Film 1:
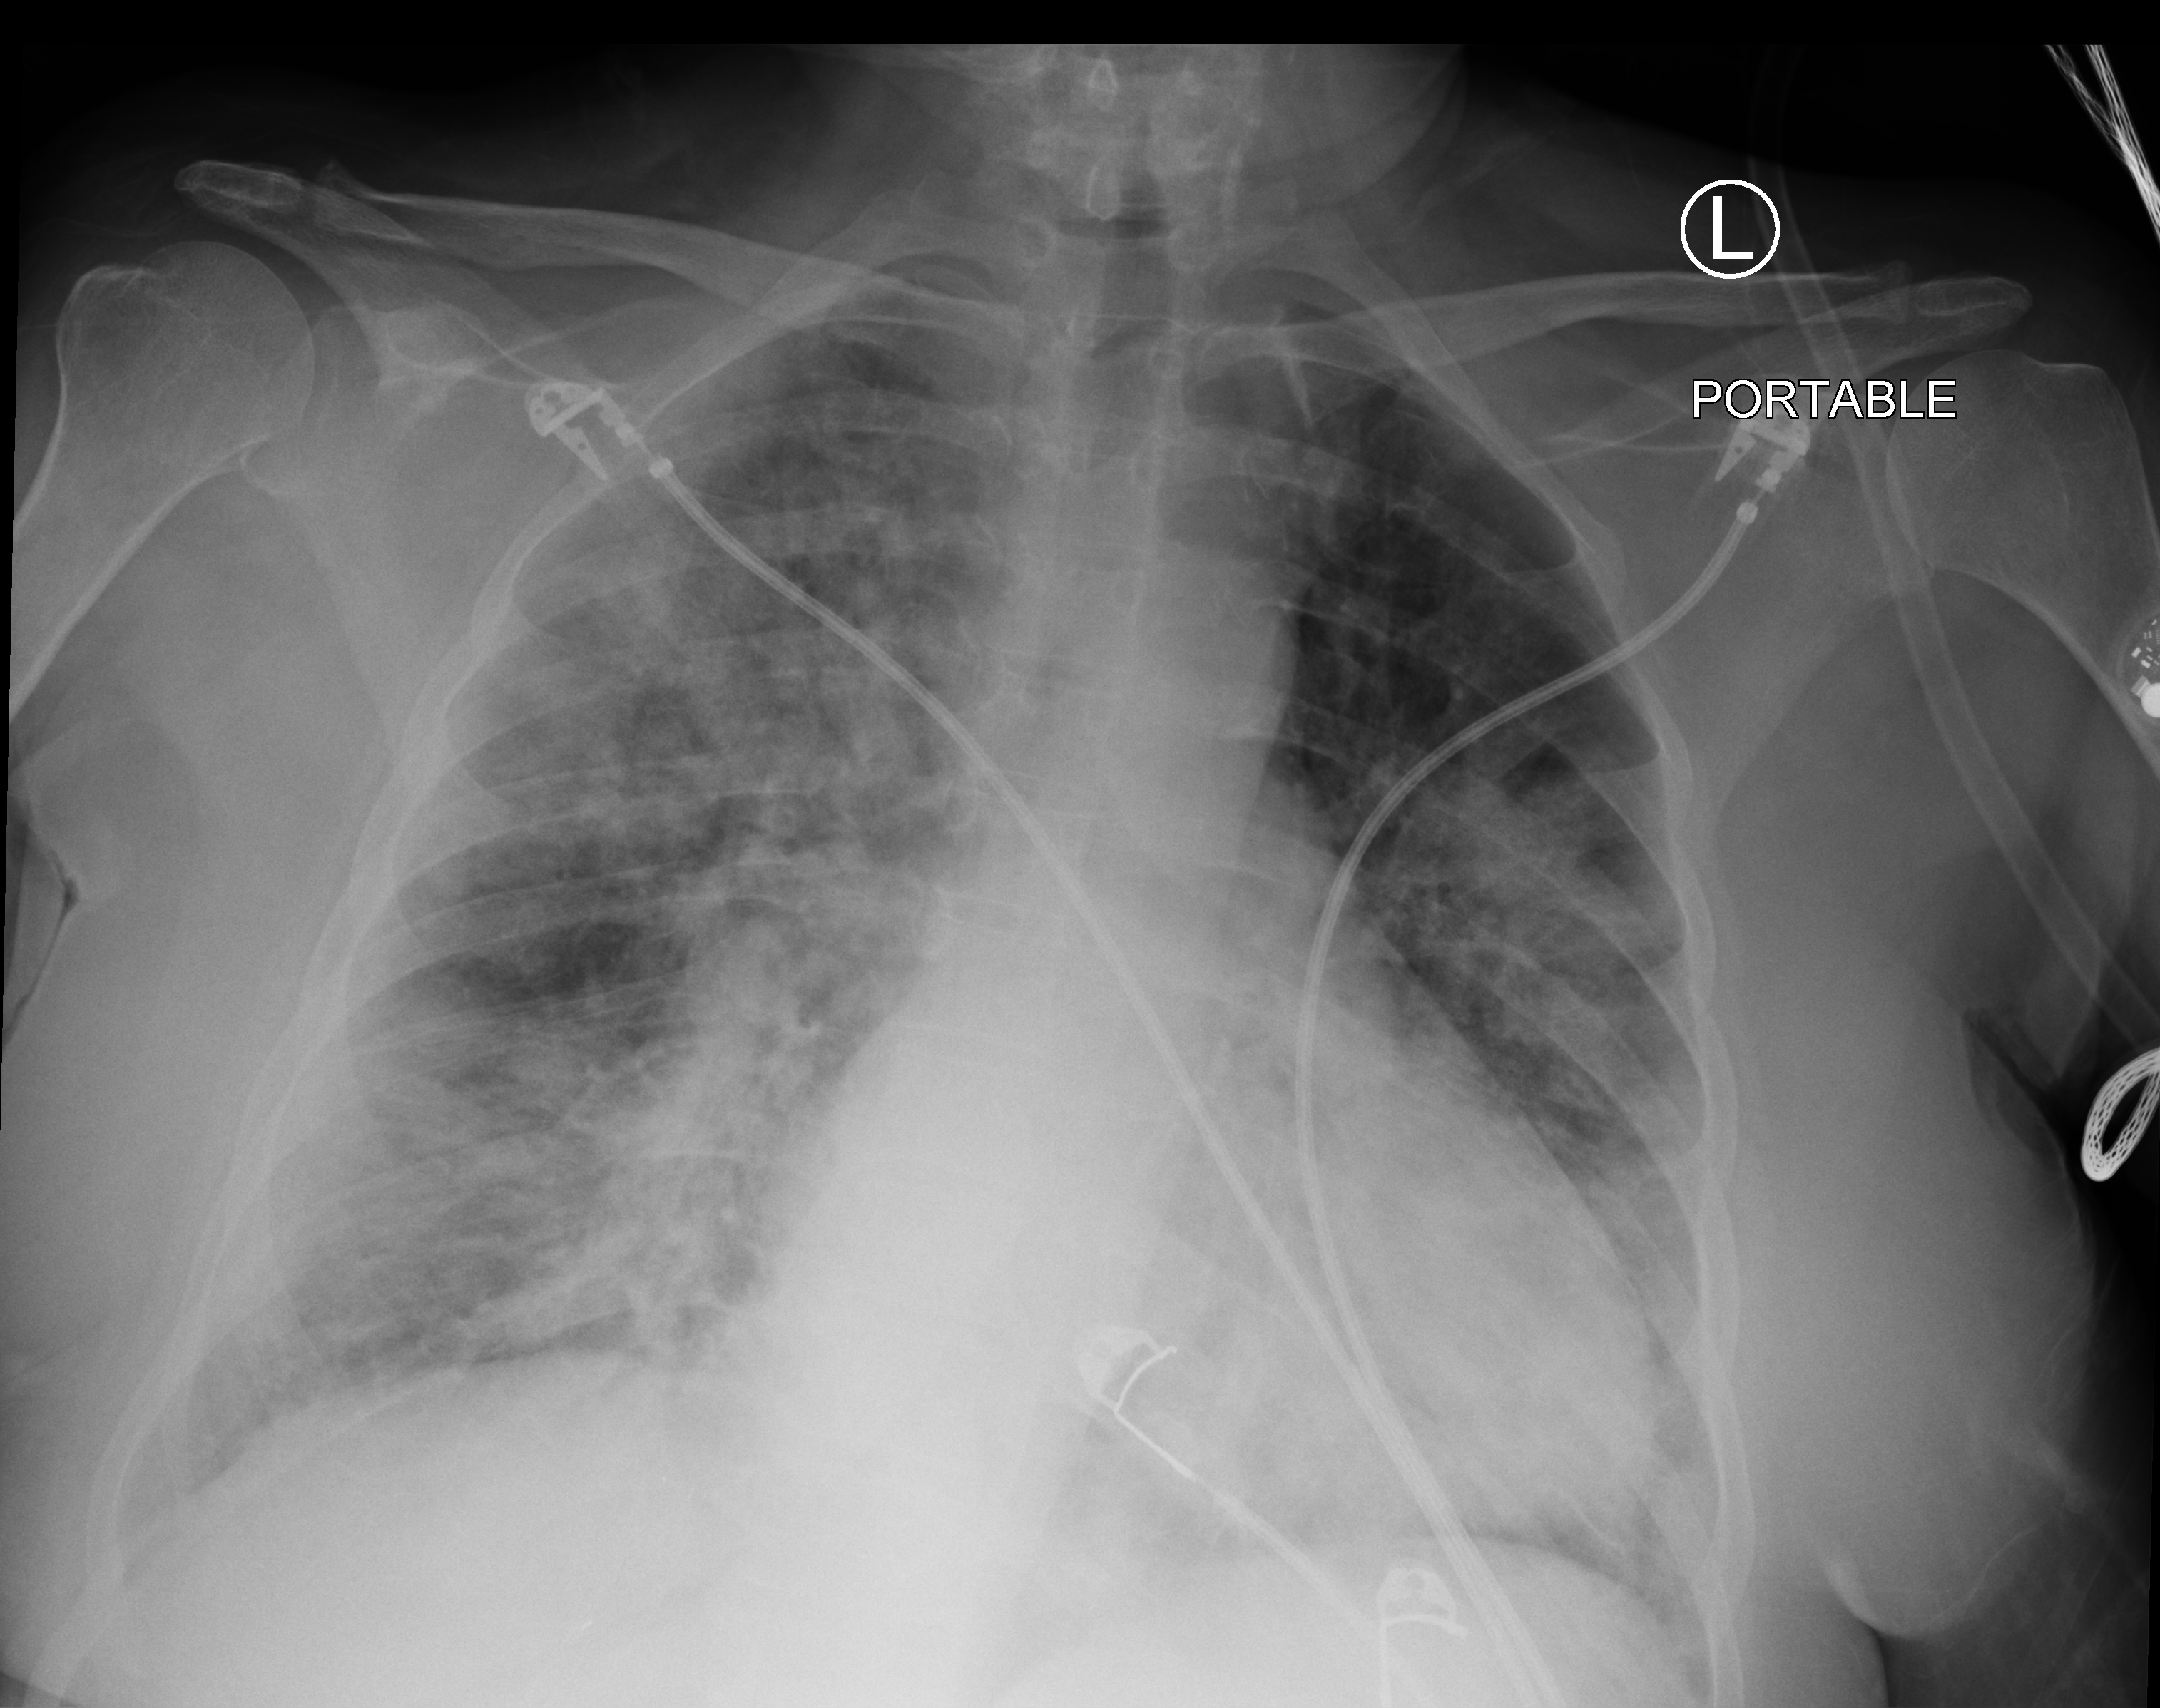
Frontal chest film.
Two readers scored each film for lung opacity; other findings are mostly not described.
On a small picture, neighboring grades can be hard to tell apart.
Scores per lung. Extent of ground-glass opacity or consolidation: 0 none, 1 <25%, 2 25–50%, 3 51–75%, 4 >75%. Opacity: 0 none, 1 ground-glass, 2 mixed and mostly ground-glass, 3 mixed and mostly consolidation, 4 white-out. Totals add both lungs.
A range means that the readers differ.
Right lung extent 4, opacity 3; left lung extent 3, opacity 2. Mean totals: extent 7 of 8, opacity 5 of 8.
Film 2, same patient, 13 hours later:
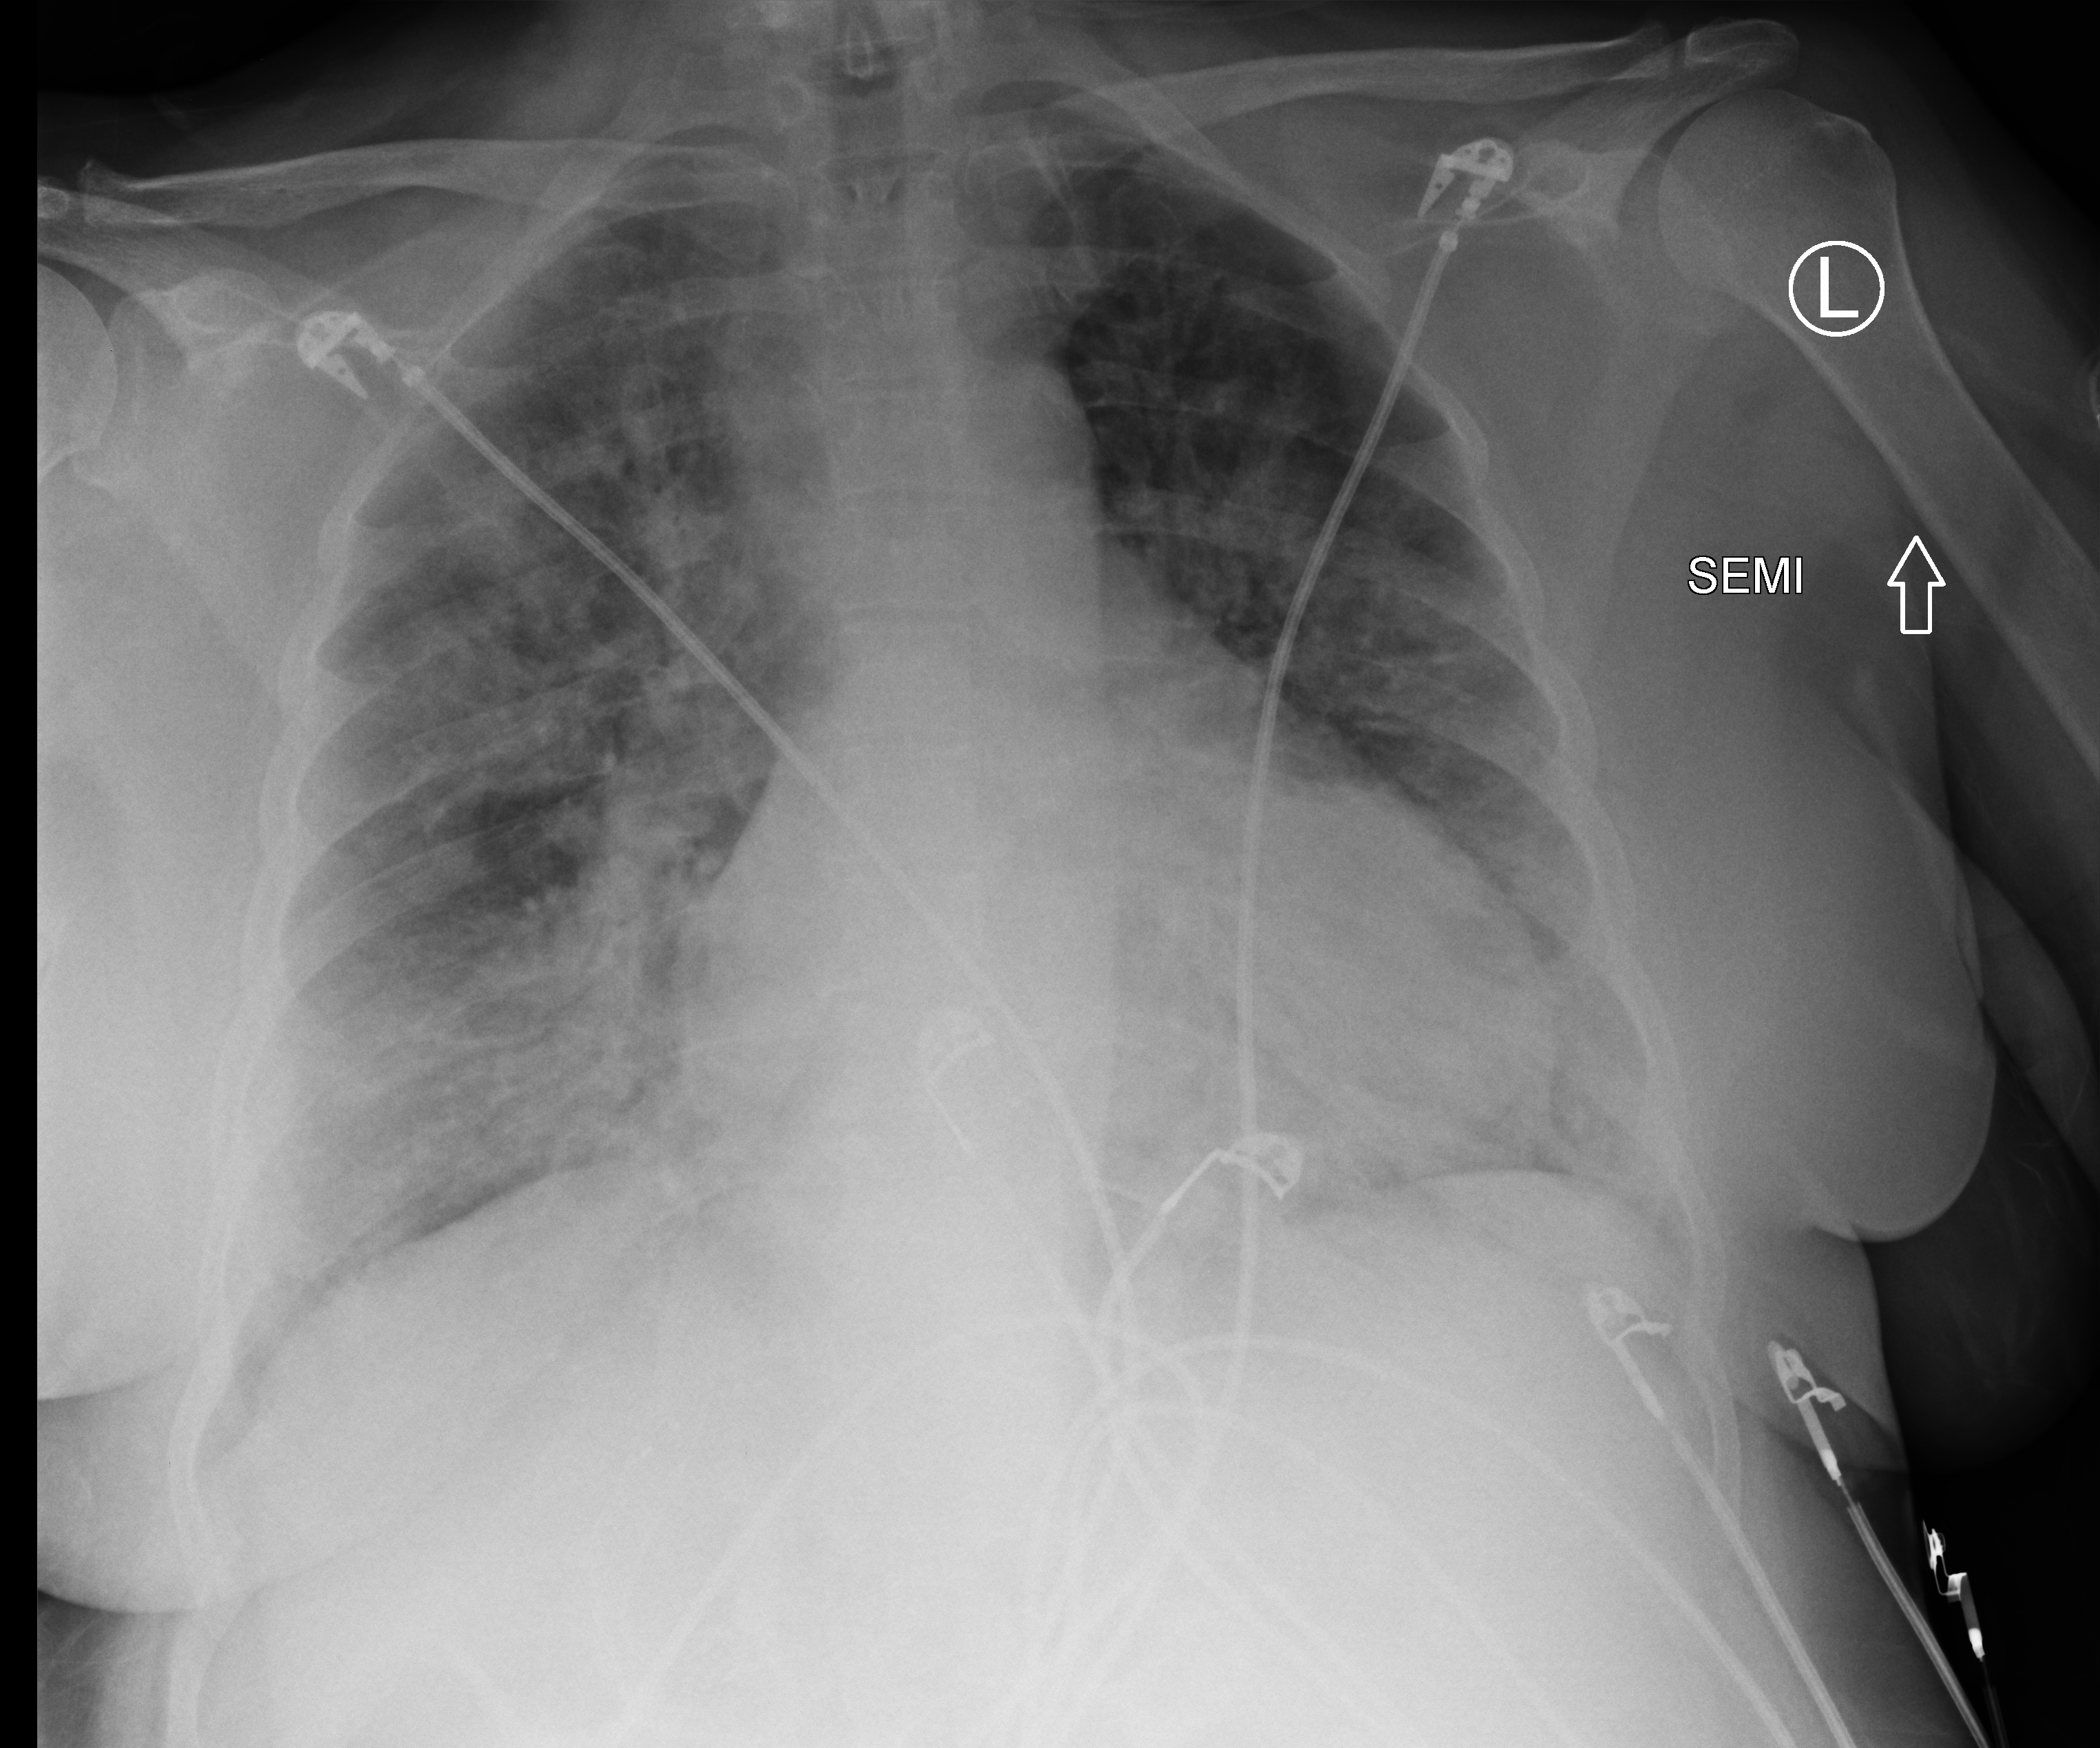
Right lung extent 4, opacity 3; left lung extent 3, opacity 1–2. Mean totals: extent 7 of 8, opacity 4.5 of 8.
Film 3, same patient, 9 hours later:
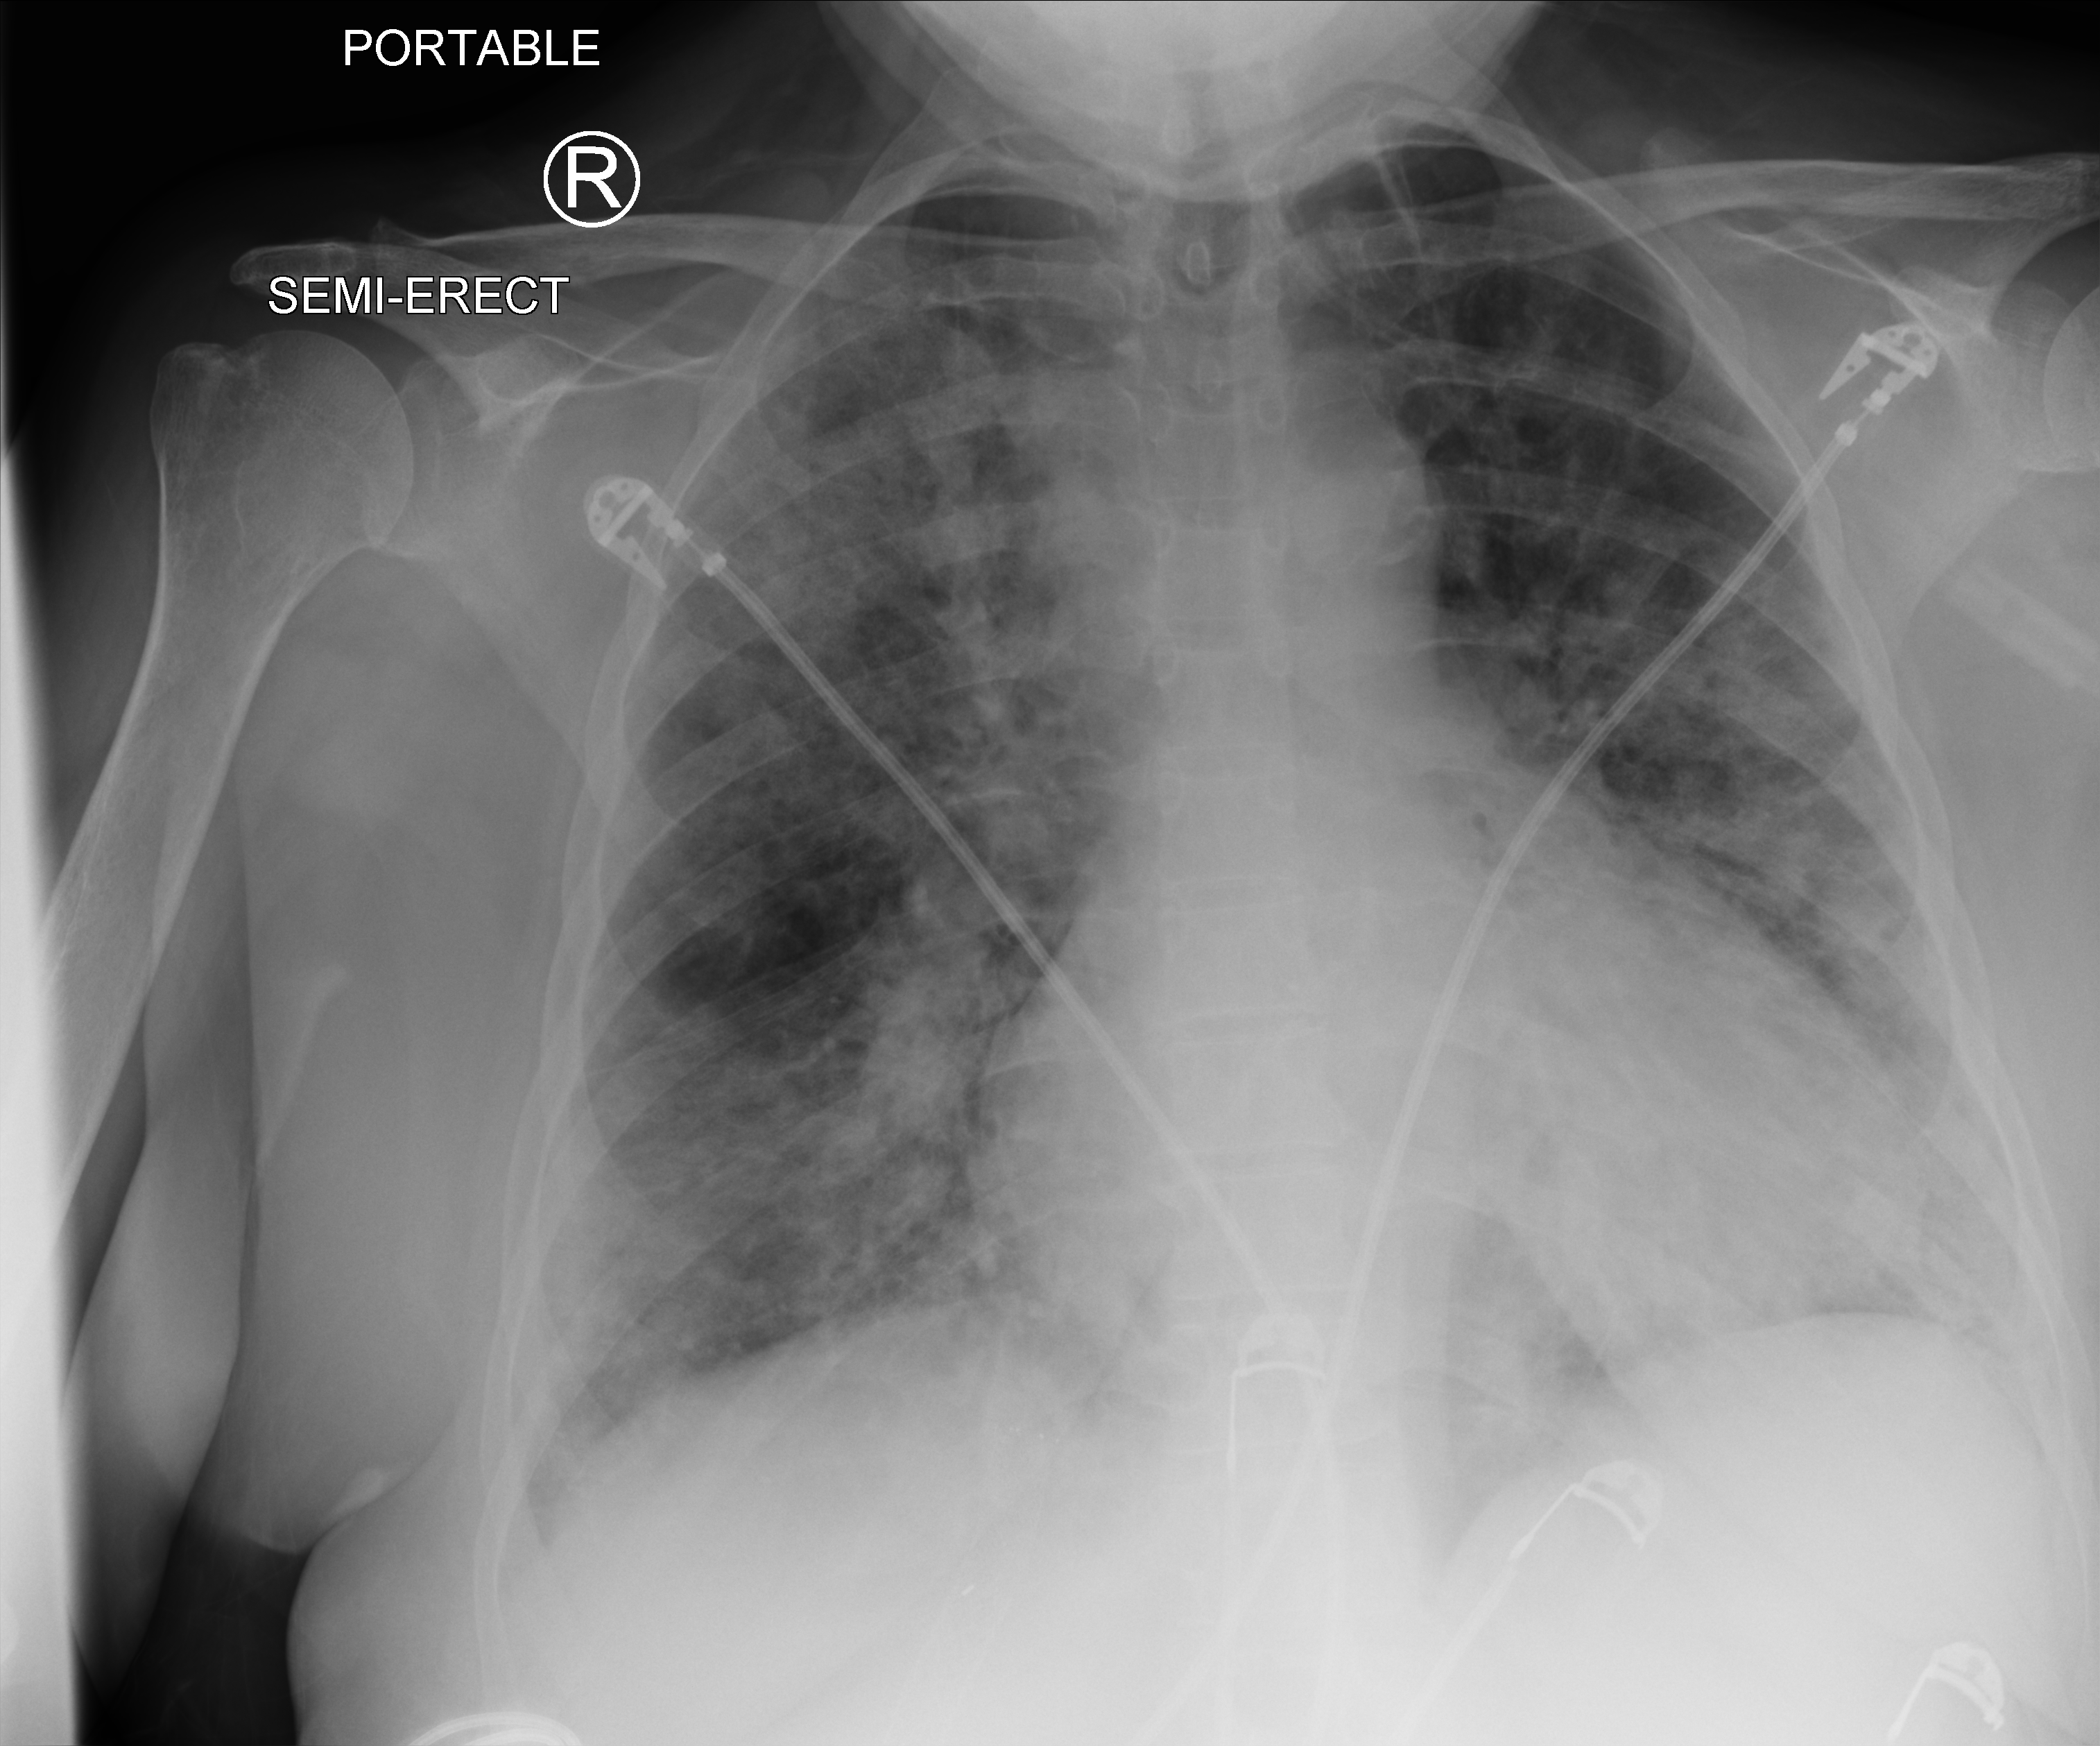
Right lung extent 4, opacity 3; left lung extent 2–3, opacity 2. Mean totals: extent 6.5 of 8, opacity 5 of 8.
From the first film to the last, mean total extent fell from 7 to 6.5 of 8.